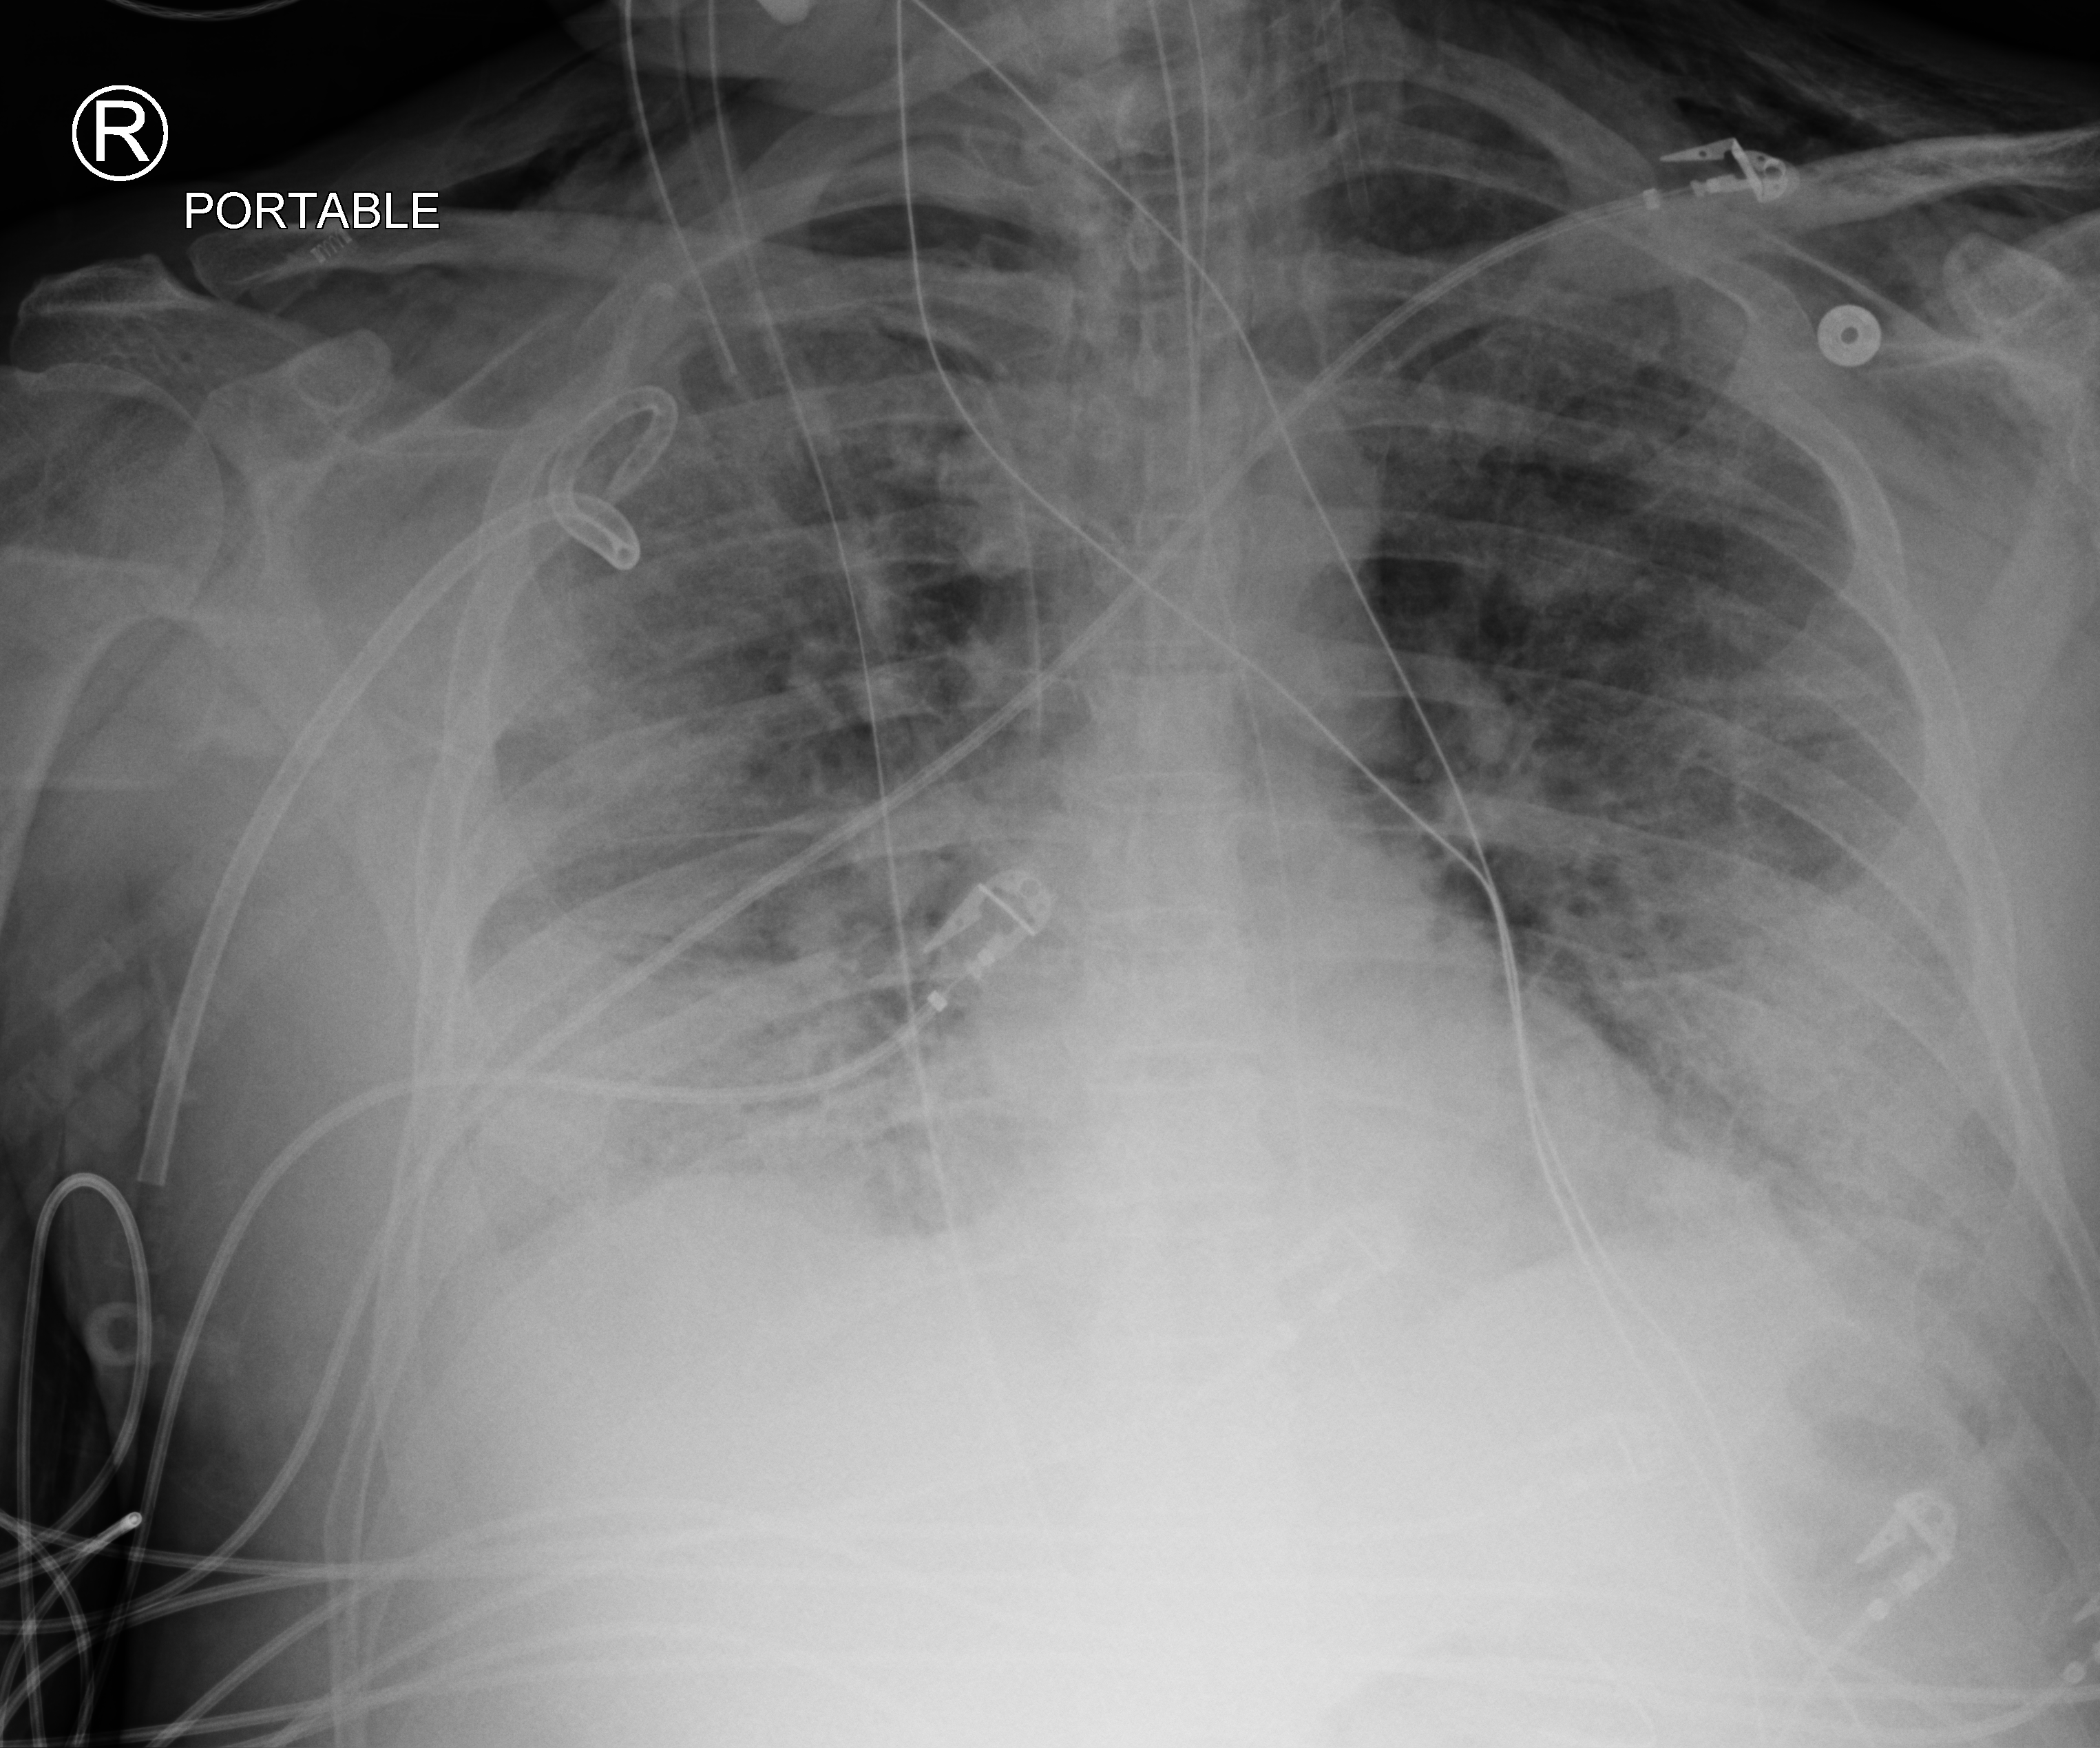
Chest X-ray, frontal view.
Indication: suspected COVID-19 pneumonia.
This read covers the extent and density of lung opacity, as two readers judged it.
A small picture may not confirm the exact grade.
Right lung: mixed opacity, mostly consolidation, involving over 75%. Left lung: mixed opacity, mostly ground-glass, involving over 75%.